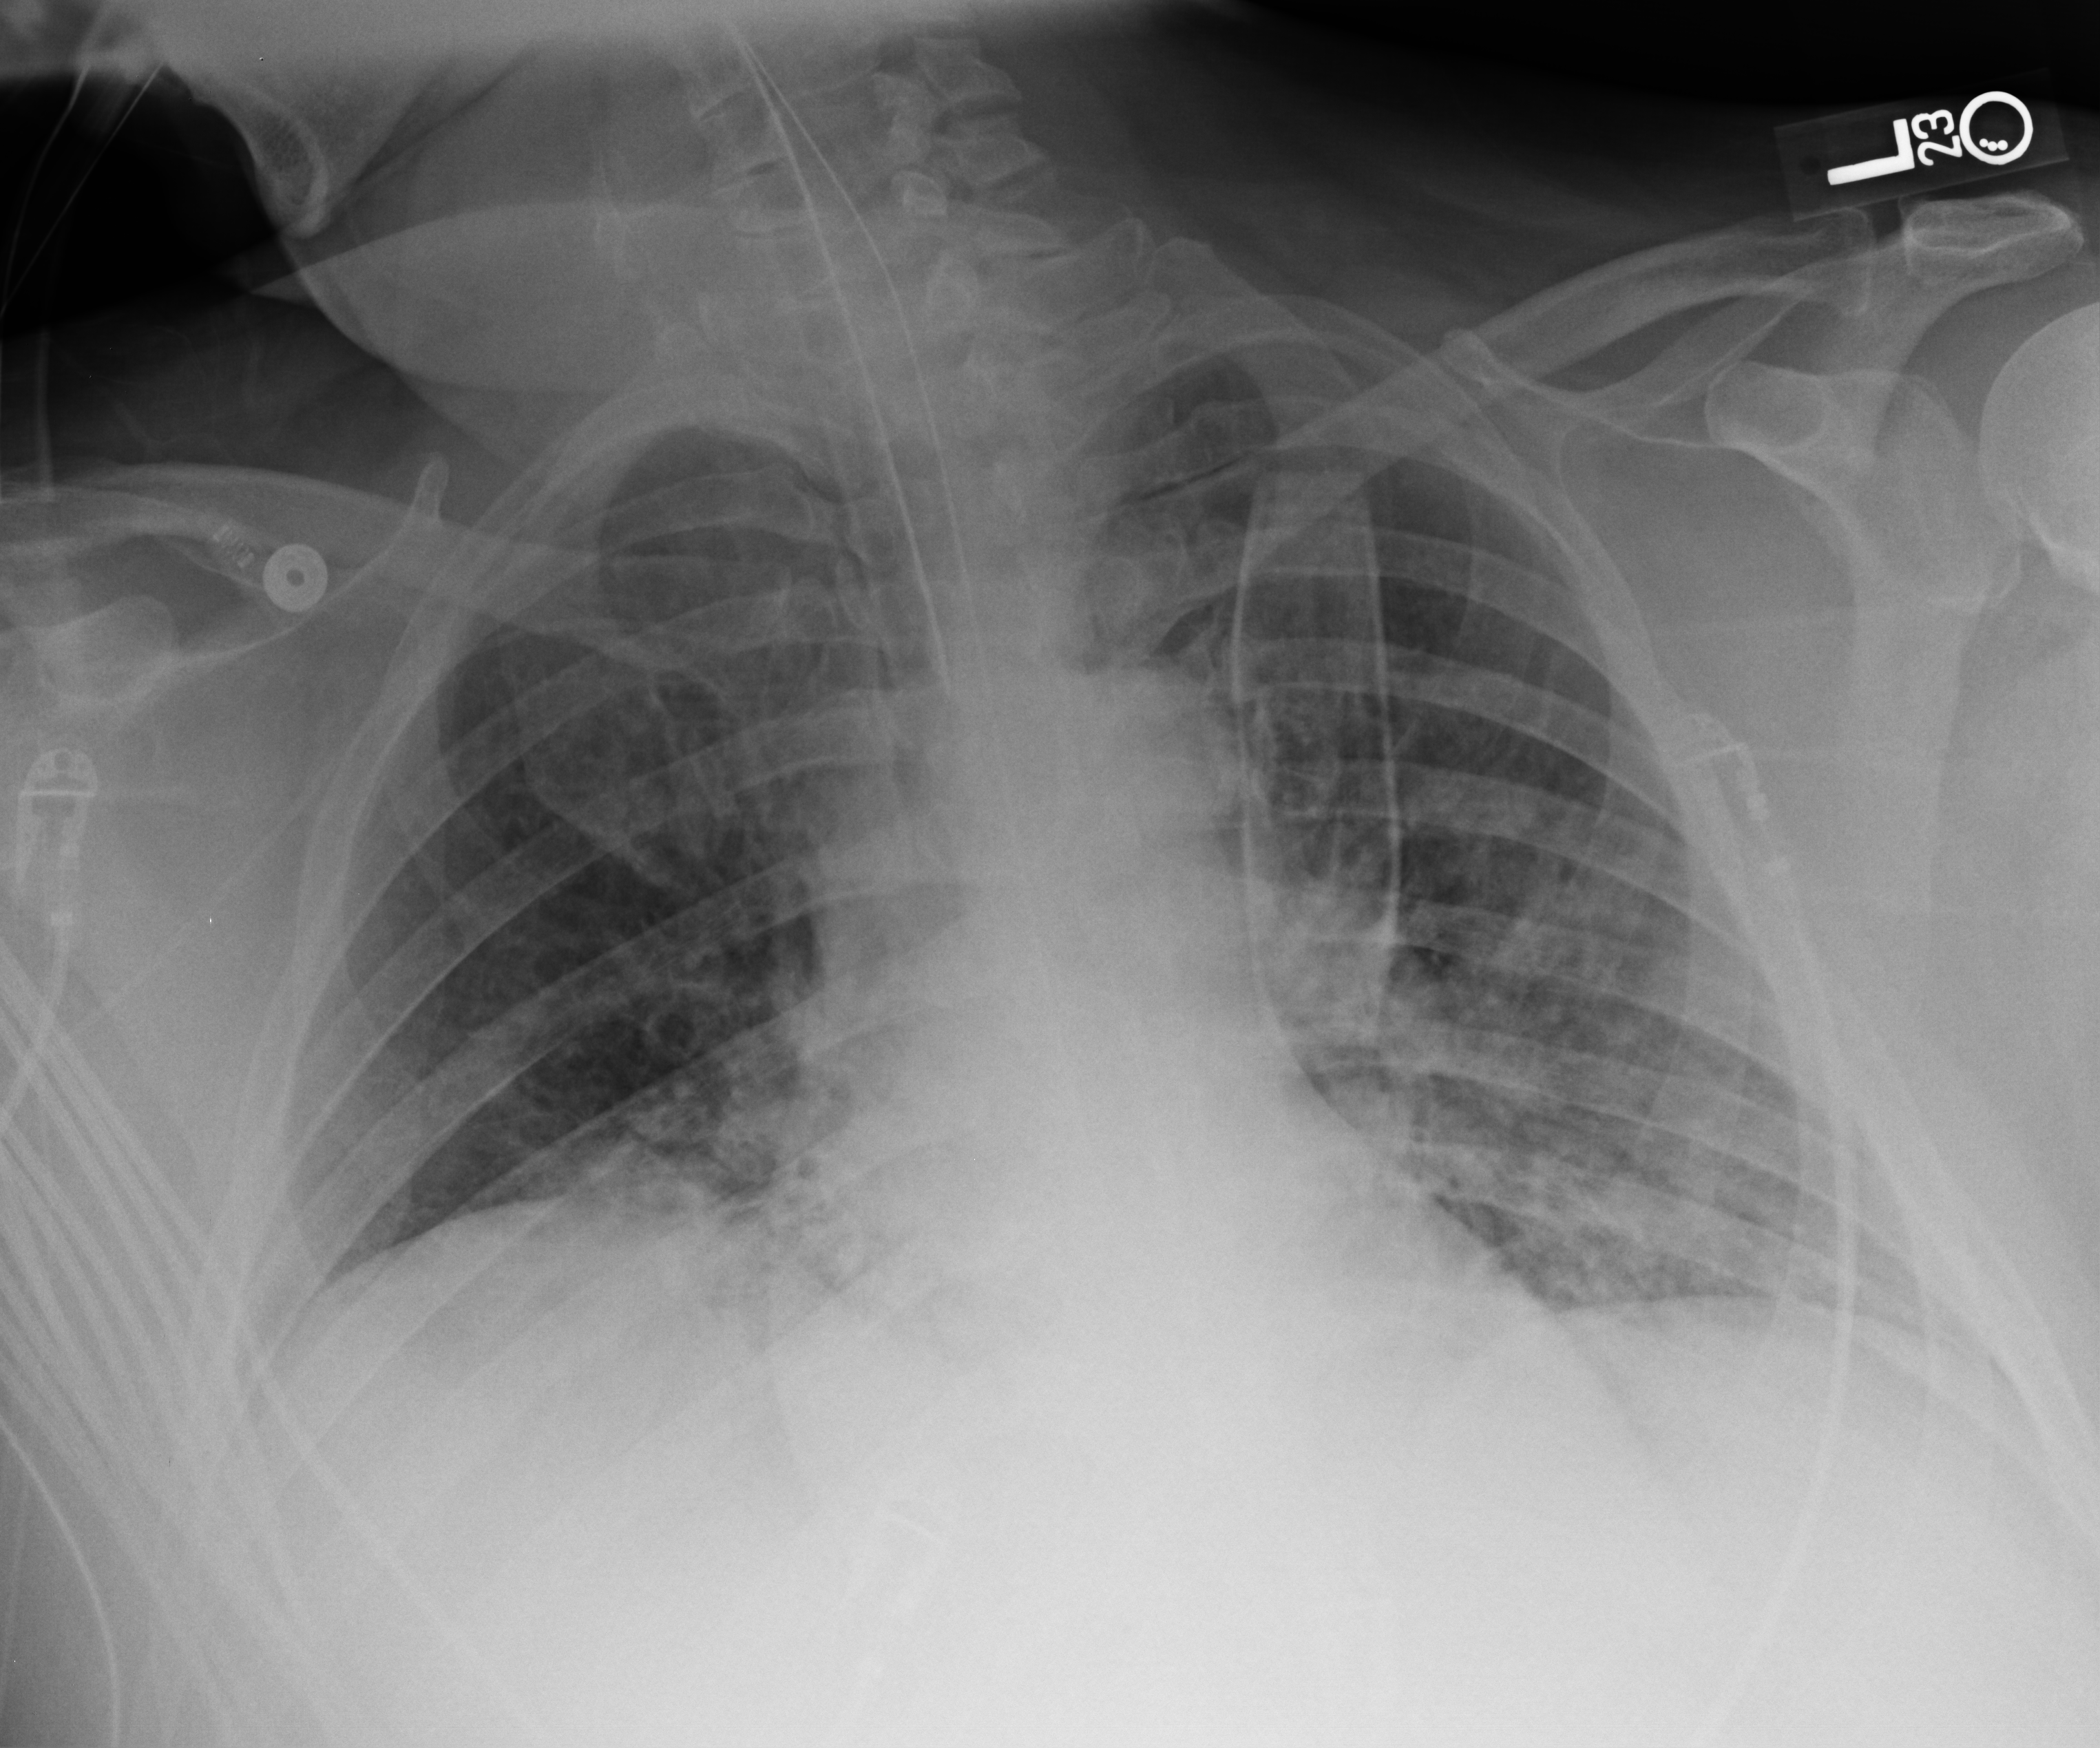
Frontal chest film.
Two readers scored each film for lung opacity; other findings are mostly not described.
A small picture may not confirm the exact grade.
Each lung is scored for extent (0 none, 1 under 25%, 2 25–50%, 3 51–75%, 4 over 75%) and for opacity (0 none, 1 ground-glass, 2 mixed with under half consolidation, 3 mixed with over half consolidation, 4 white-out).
Reader 1: extent right 1, left 2 (total 3); opacity right 1, left 1 (total 2).
Reader 2: extent right 1, left 2 (total 3); opacity right 1, left 1 (total 2).